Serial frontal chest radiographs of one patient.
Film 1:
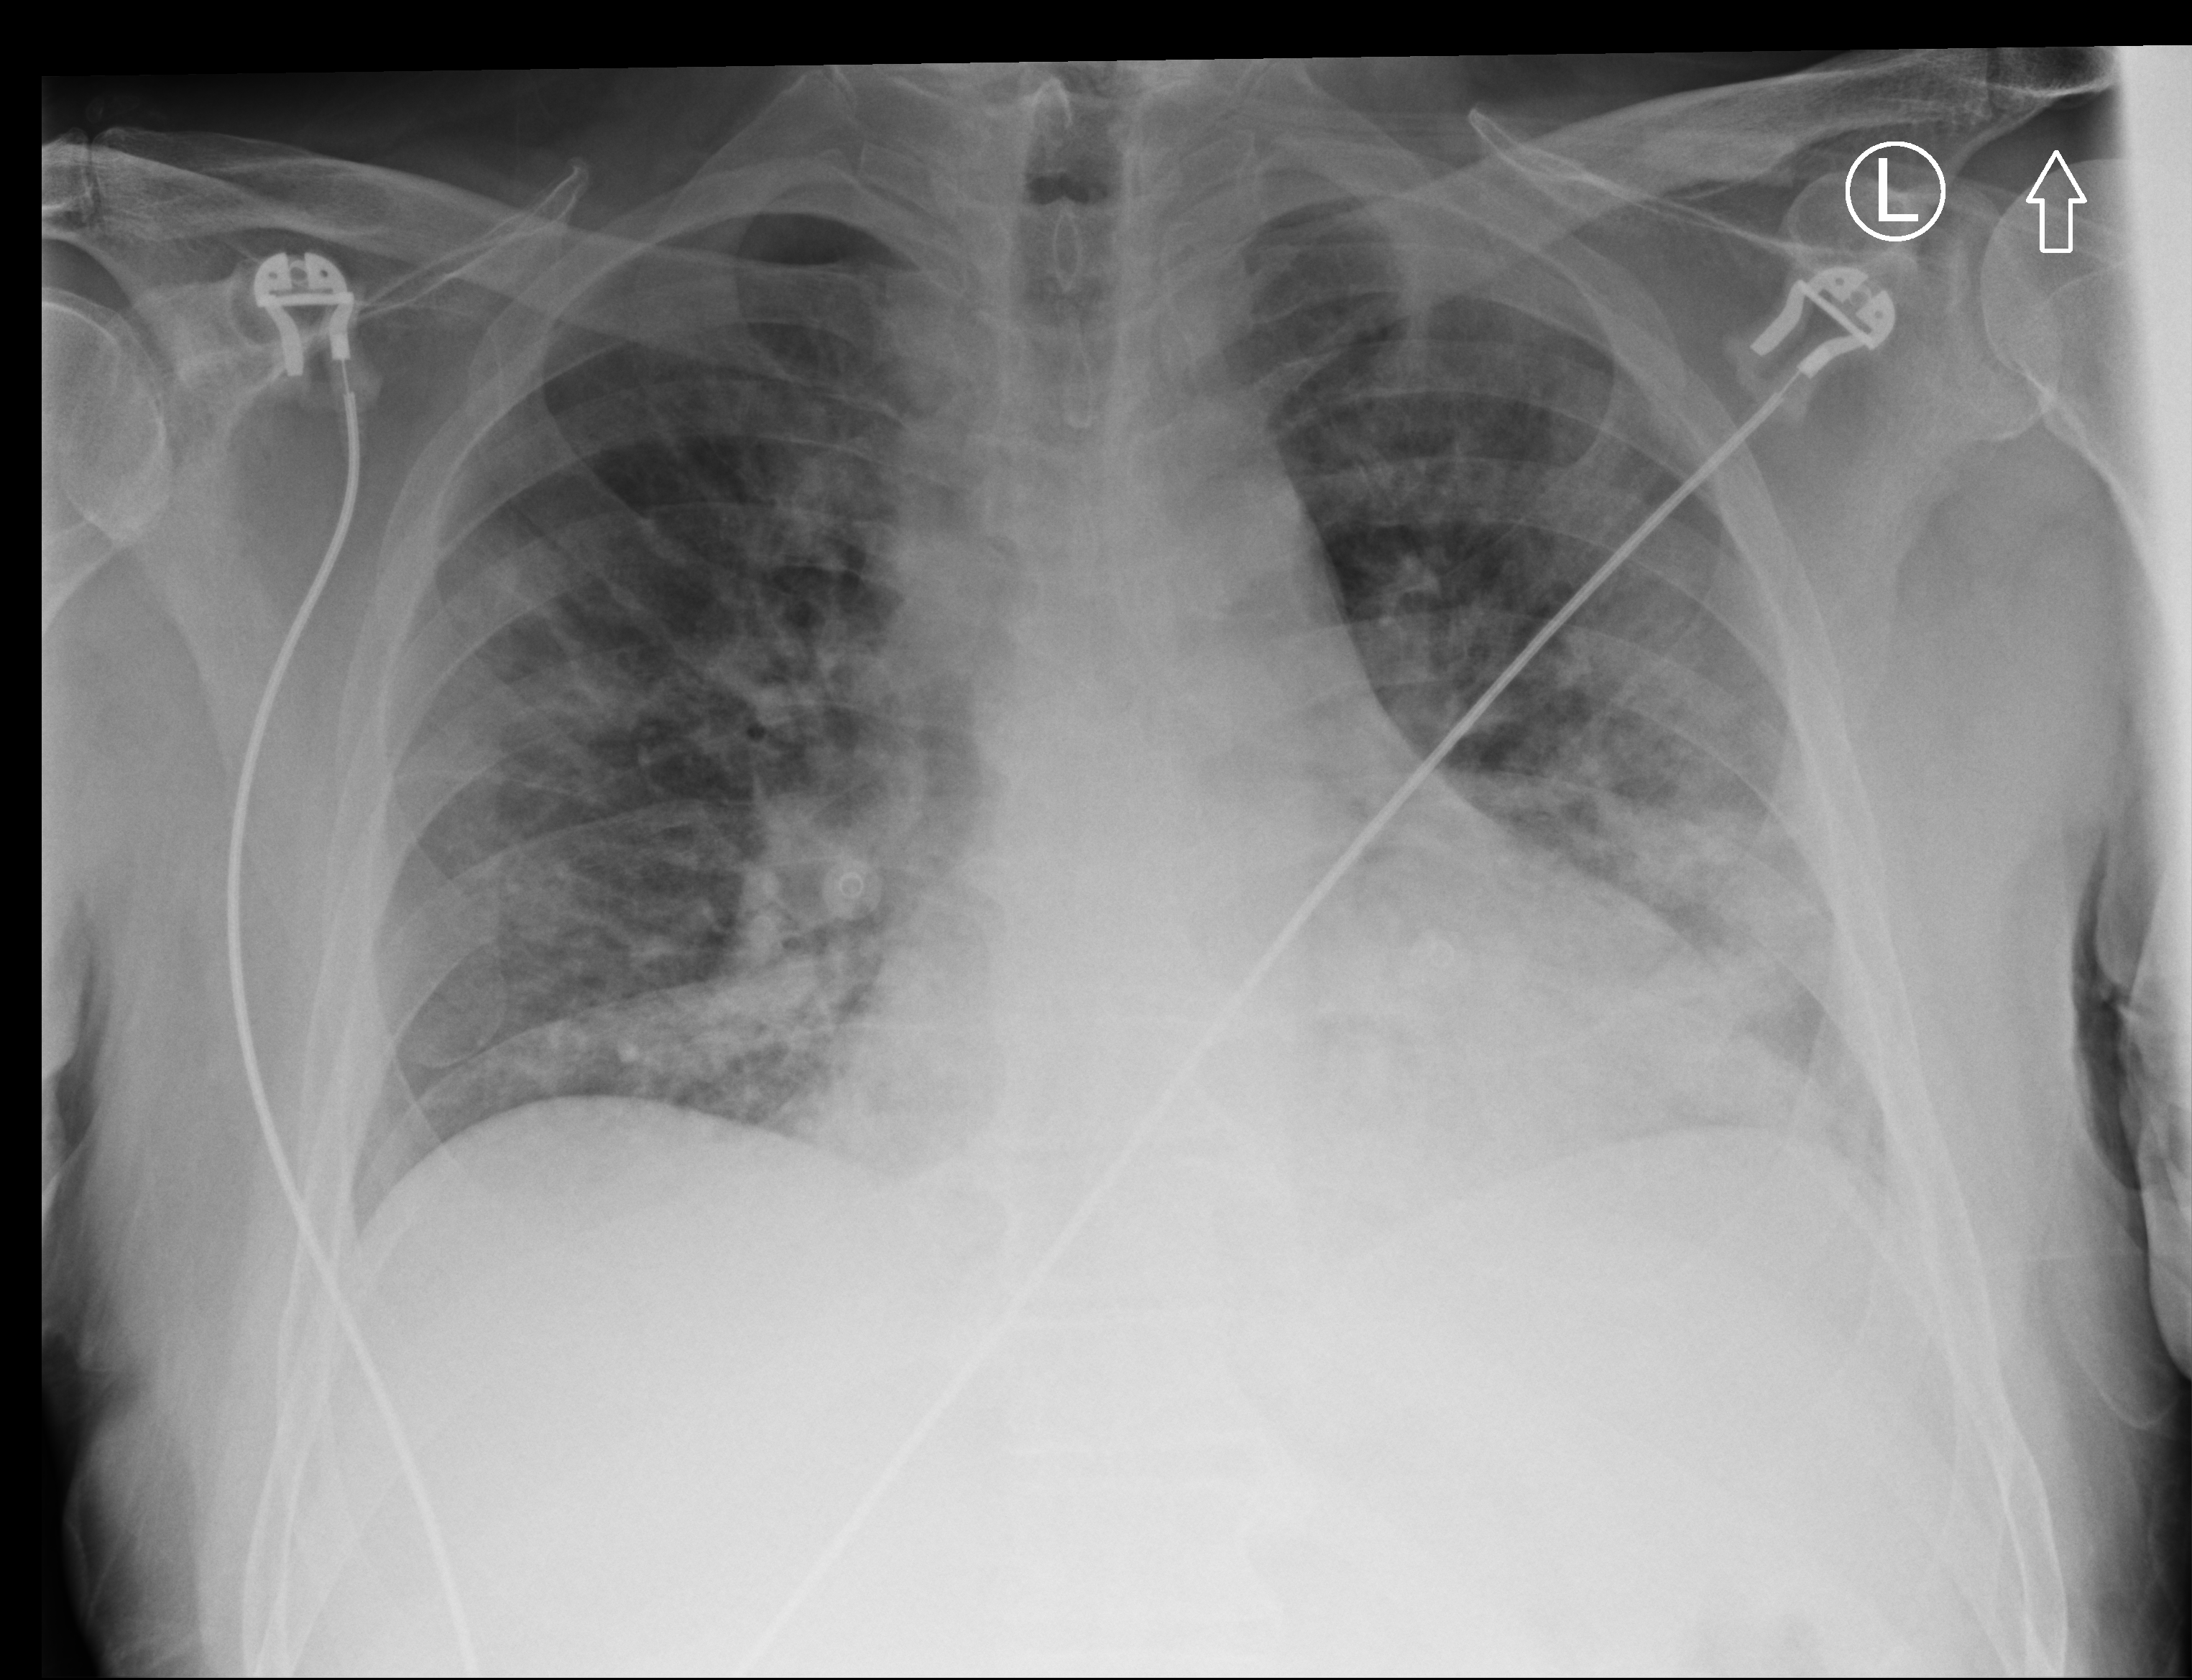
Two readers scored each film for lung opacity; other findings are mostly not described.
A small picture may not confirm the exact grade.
Right lung: mixed opacity, mostly ground-glass, involving 51–100% (readers differ). Left lung: mixed opacity, mostly ground-glass, involving over 75%.
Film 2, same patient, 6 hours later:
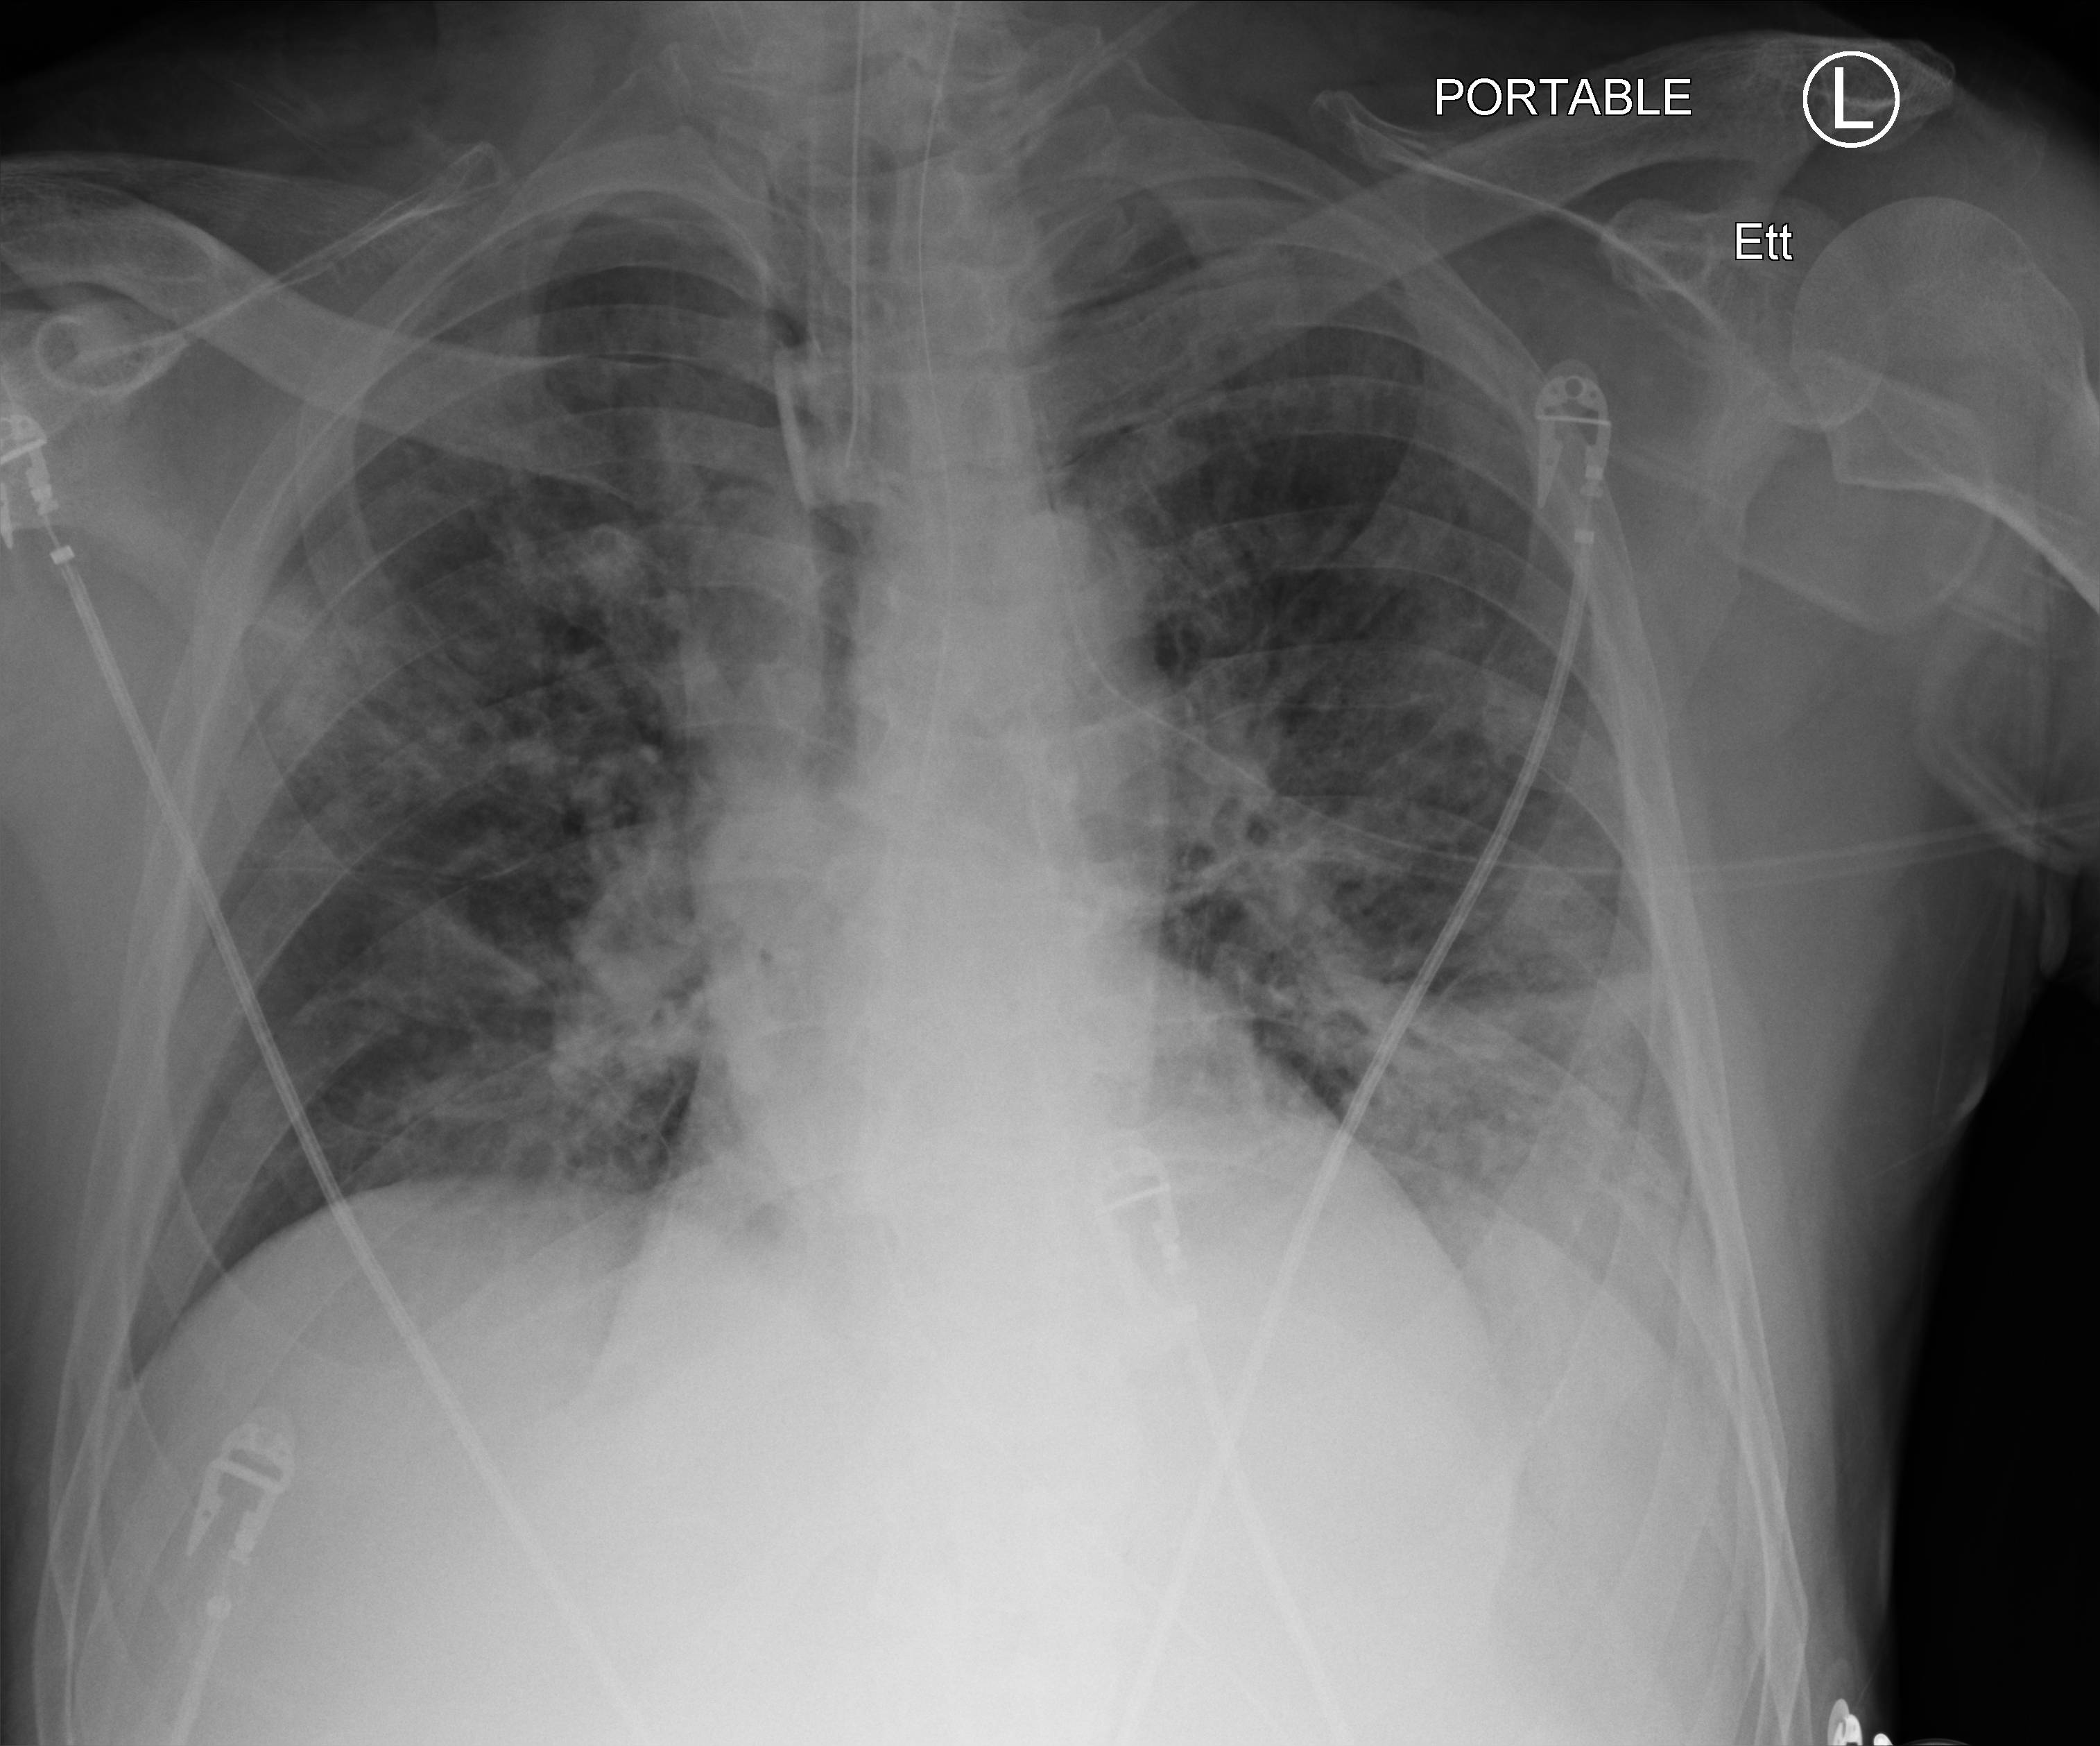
Right lung: mixed opacity, mostly ground-glass, involving 51–100% (readers differ). Left lung: mixed opacity, mostly ground-glass, involving 25–75% (readers differ).
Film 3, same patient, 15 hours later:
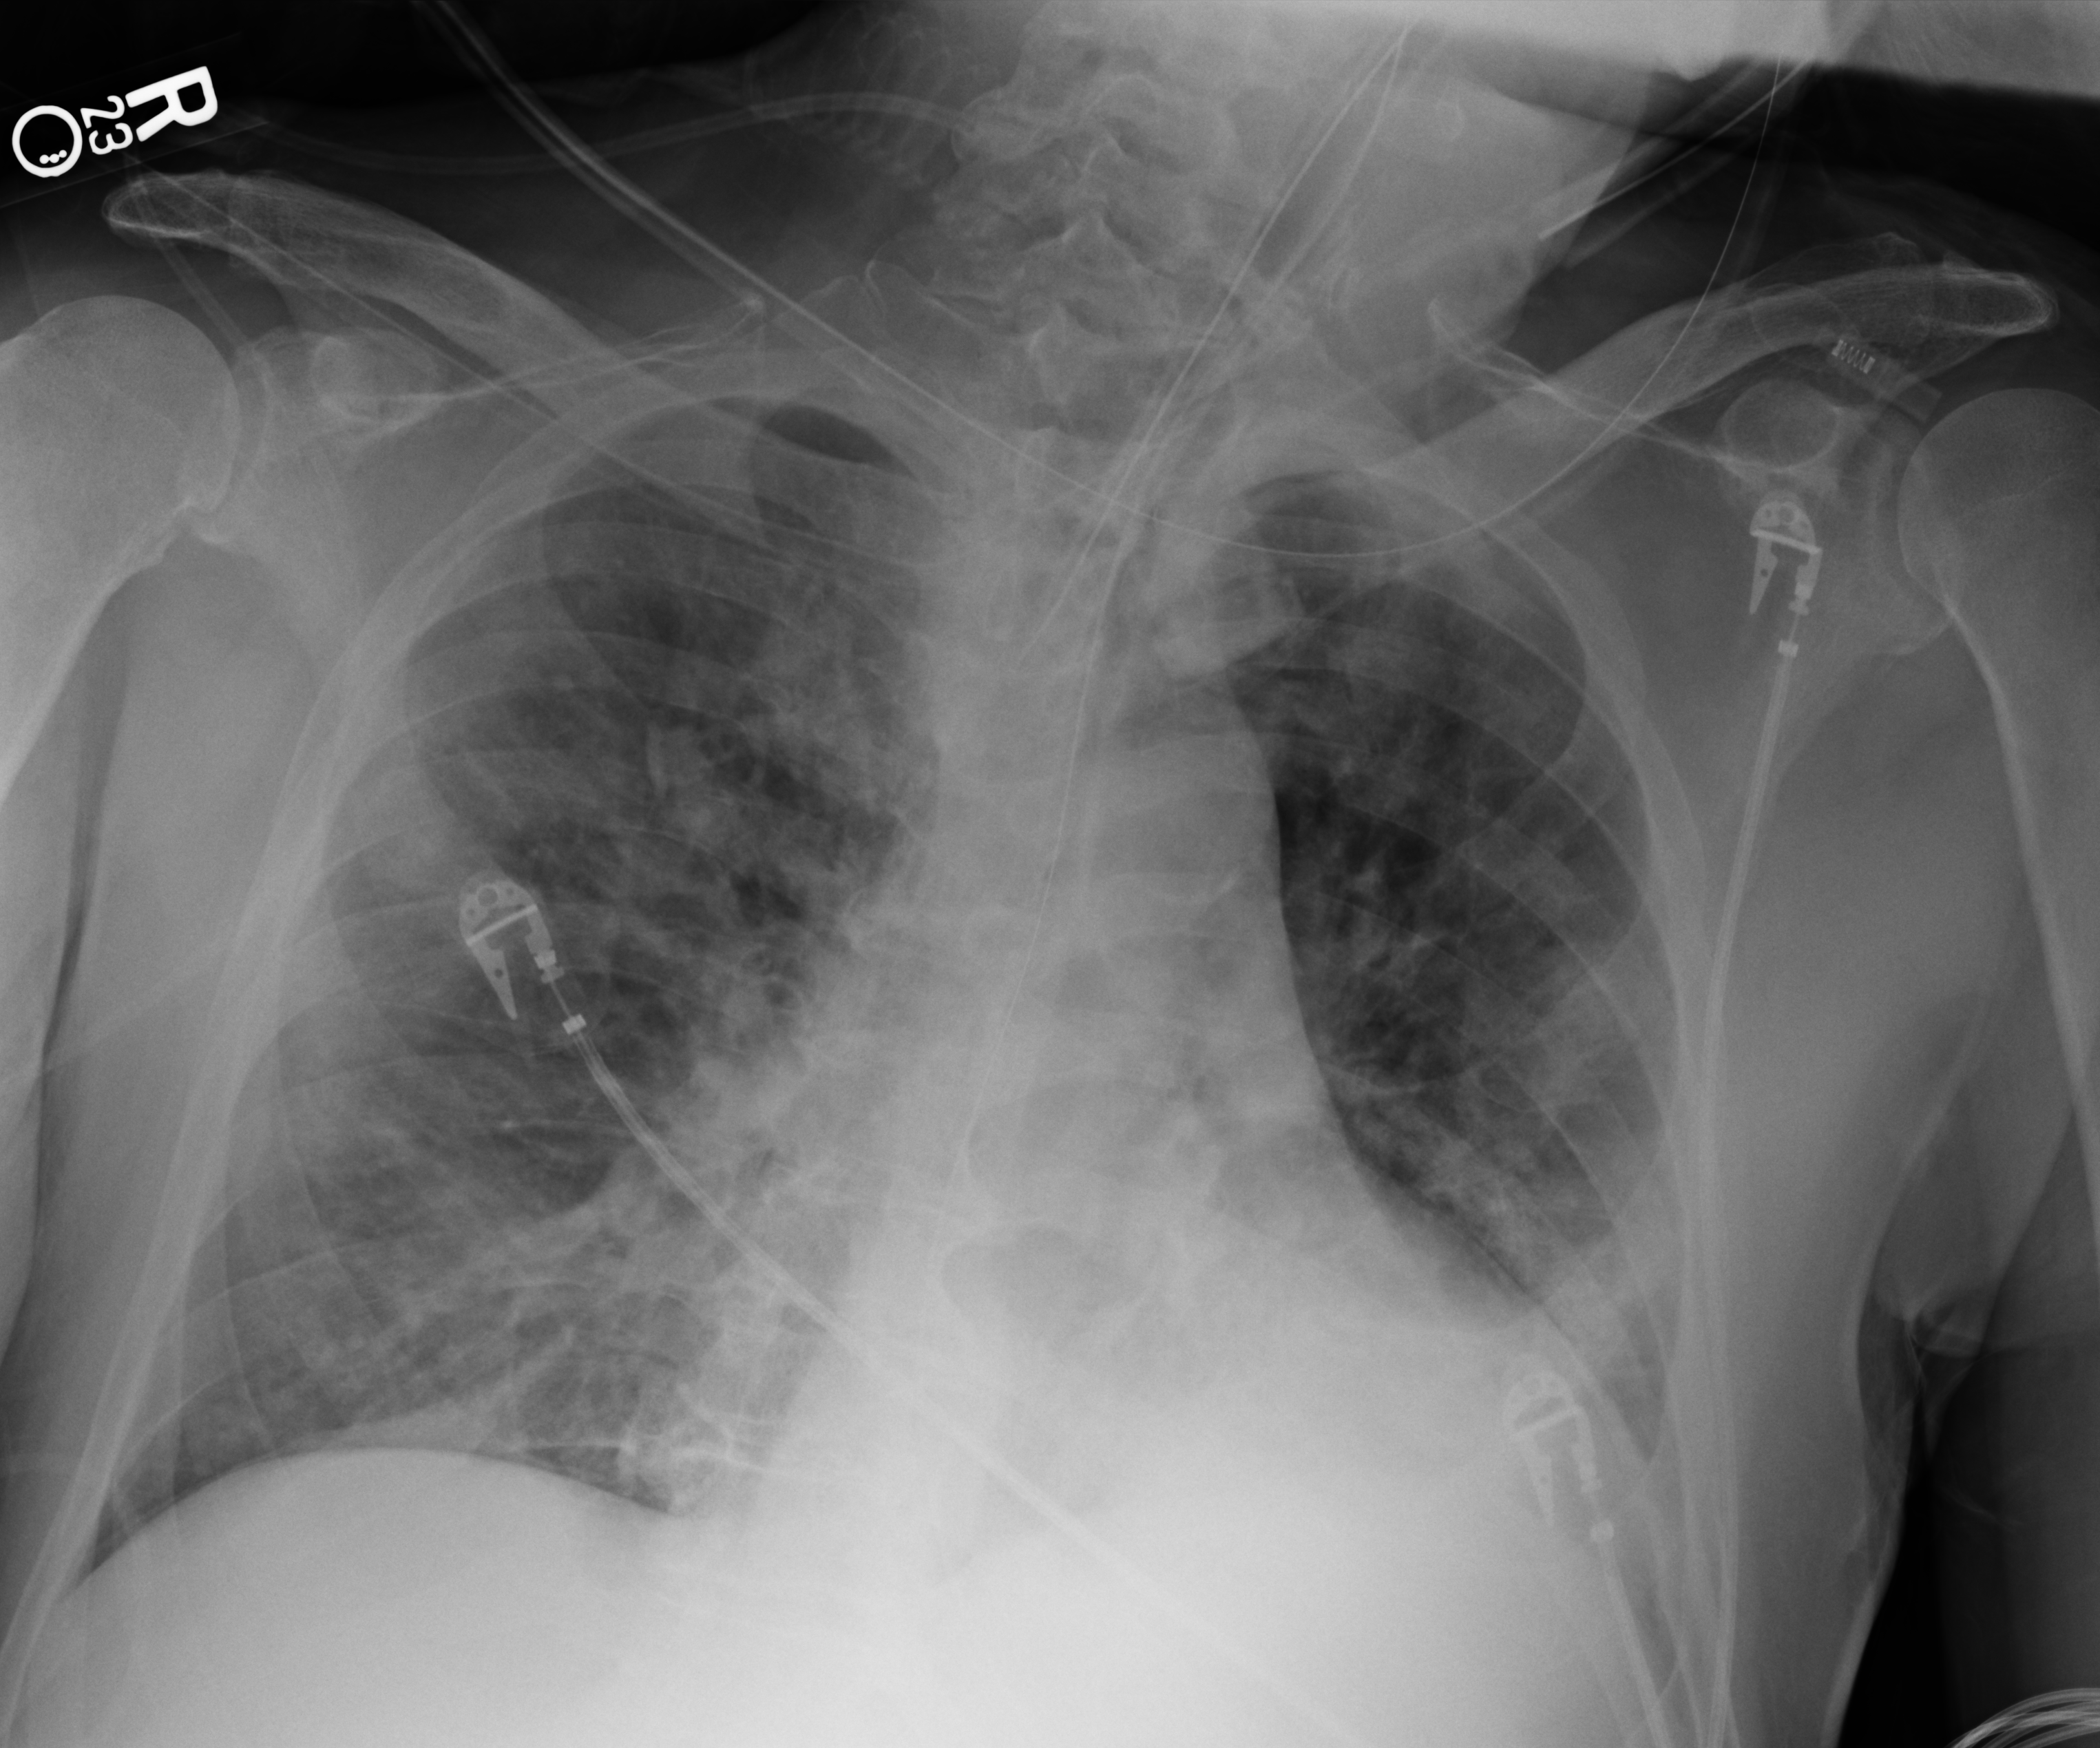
Right lung: mixed opacity, mostly ground-glass, involving over 75%. Left lung: mixed opacity, mostly ground-glass, involving over 75%.
From the first film to the last, mean total extent rose from 7.5 to 8 of 8.